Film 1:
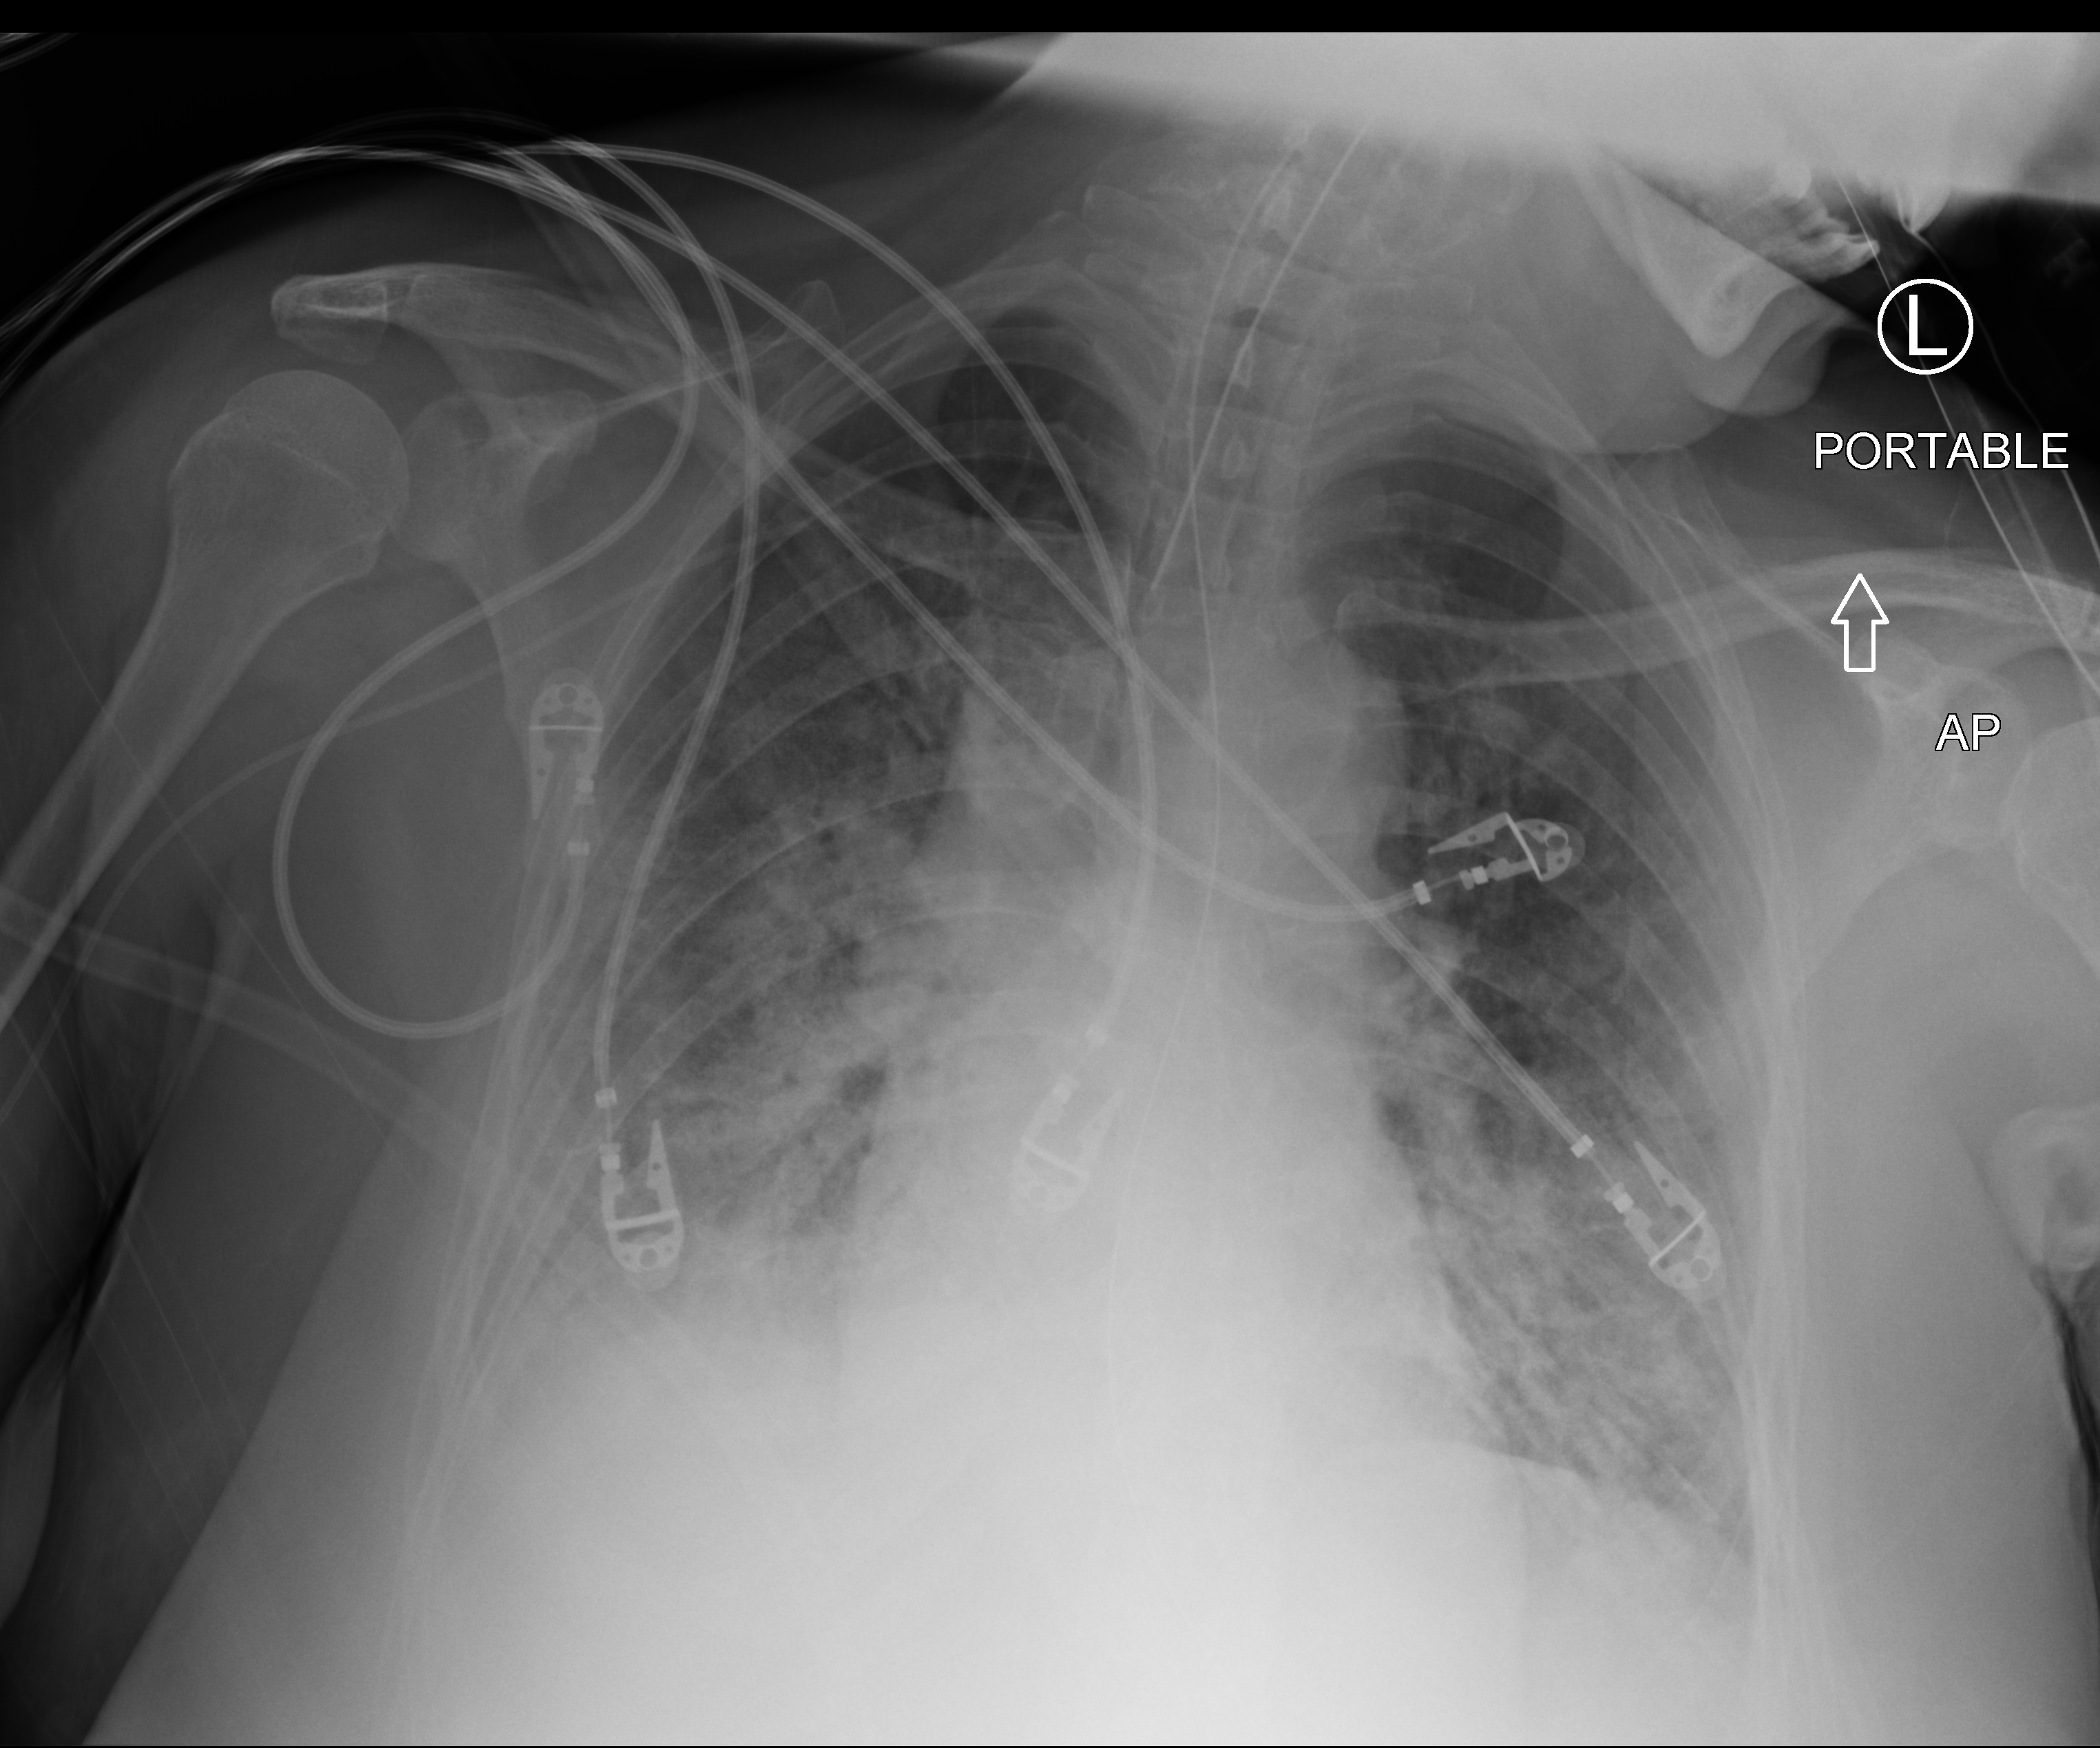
Frontal chest radiograph.
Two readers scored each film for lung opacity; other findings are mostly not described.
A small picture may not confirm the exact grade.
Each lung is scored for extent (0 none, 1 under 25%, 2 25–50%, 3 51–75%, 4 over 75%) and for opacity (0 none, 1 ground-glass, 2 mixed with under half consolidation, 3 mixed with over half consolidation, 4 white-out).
Reader 1: extent right 4, left 3 (total 7); opacity right 3, left 3 (total 6).
Reader 2: extent right 3, left 4 (total 7); opacity right 2, left 3 (total 5).
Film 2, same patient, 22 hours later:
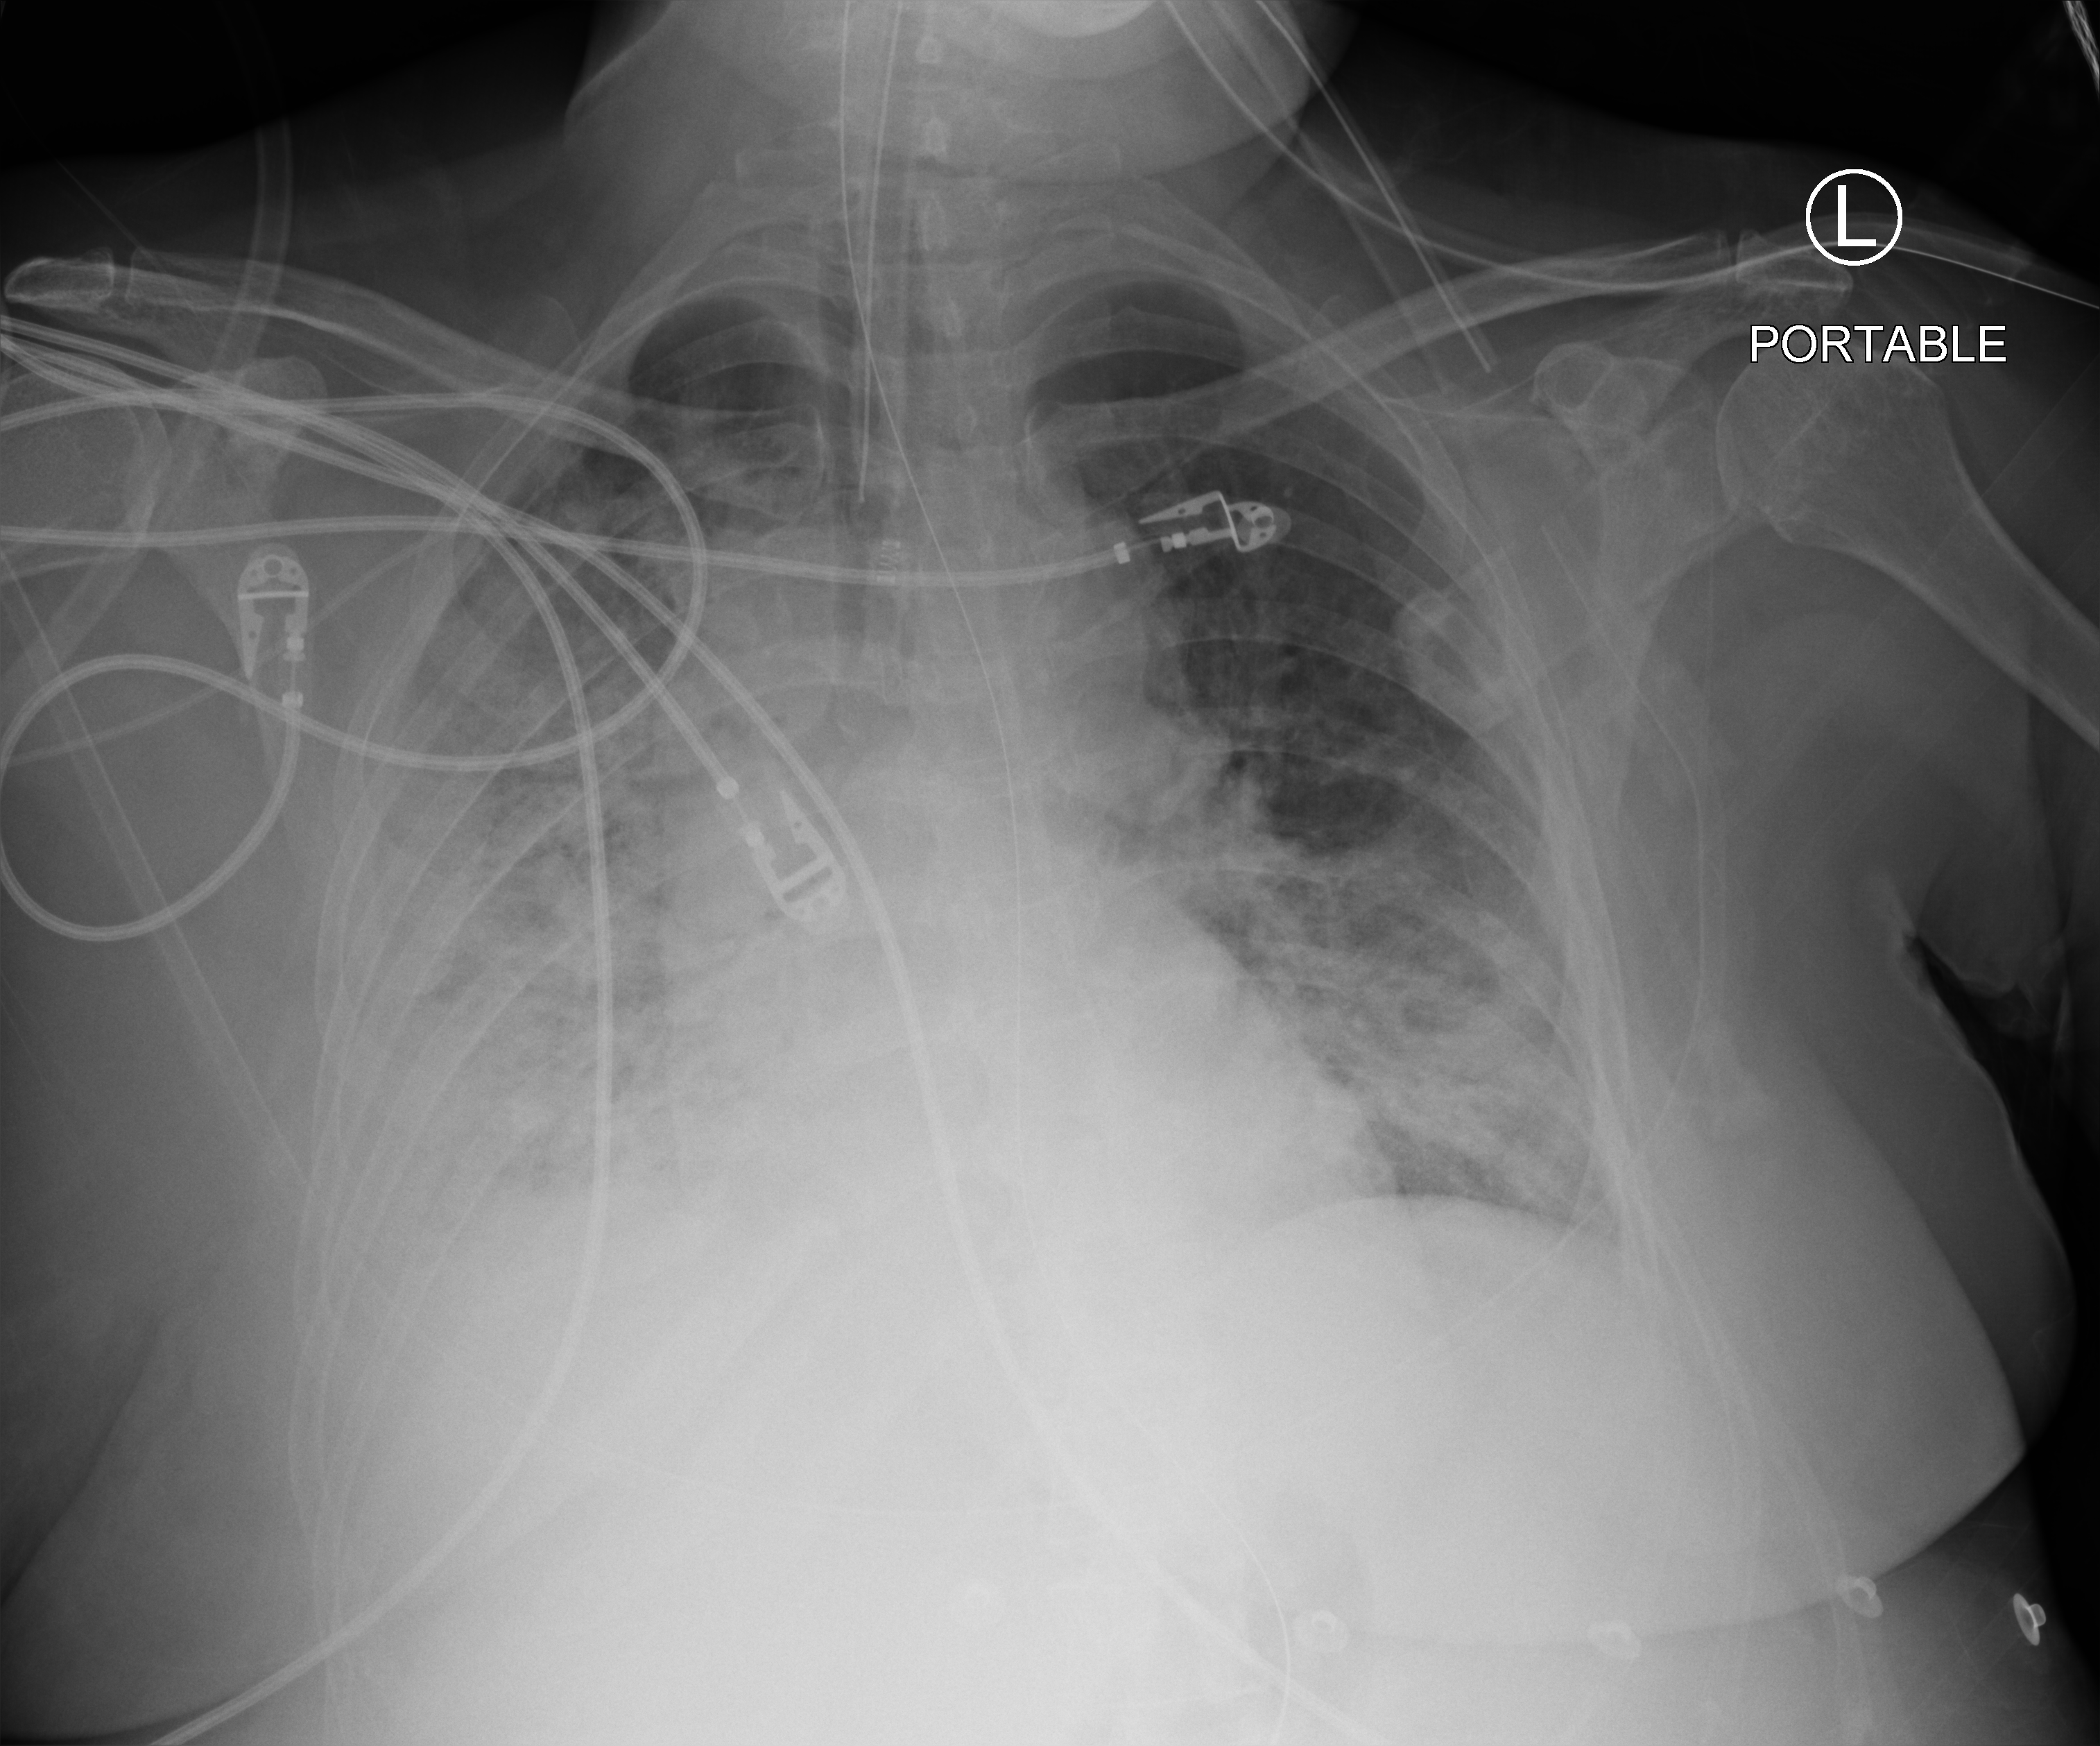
Reader 1: extent right 4, left 3 (total 7); opacity right 3, left 3 (total 6).
Reader 2: extent right 3, left 3 (total 6); opacity right 3, left 2 (total 5).
From the first film to the last, mean total extent fell from 7 to 6.5 of 8.